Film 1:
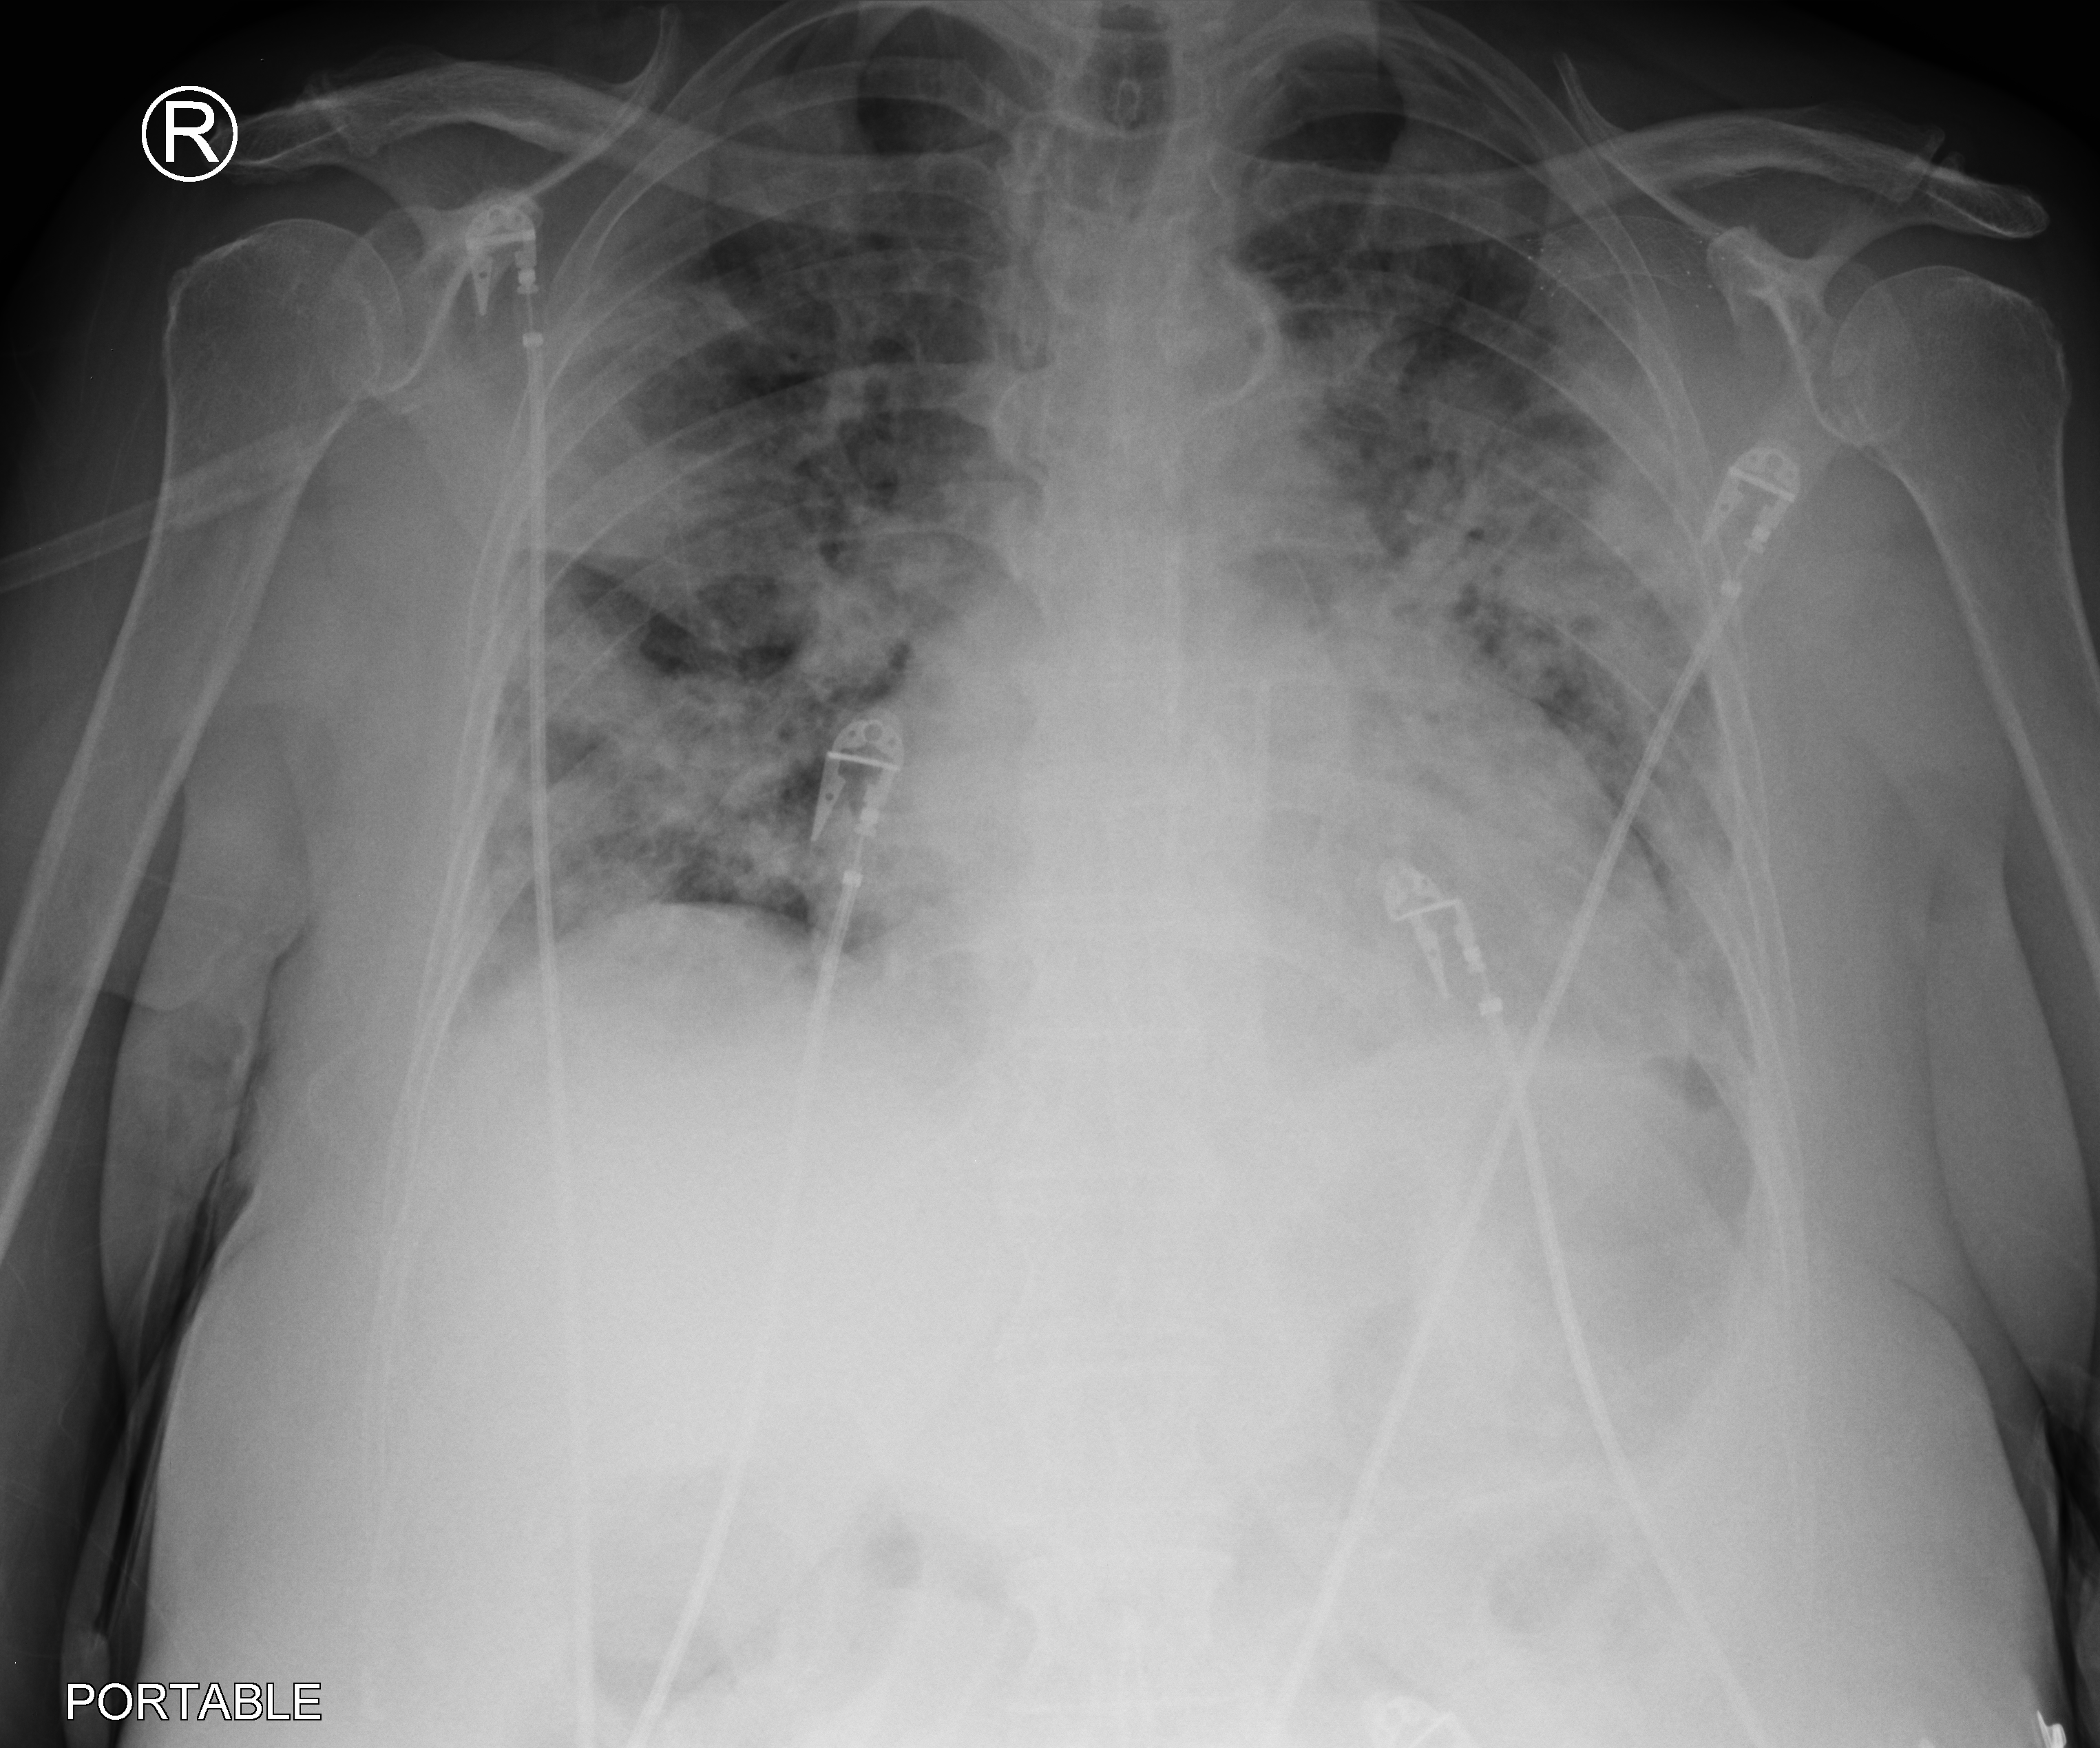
Frontal chest radiograph.
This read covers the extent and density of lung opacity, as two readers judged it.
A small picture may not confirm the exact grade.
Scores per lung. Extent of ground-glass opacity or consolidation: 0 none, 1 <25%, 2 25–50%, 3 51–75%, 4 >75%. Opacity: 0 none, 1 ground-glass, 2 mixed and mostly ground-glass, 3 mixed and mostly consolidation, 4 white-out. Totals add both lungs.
Reader 1: extent right 4, left 4 (total 8); opacity right 3, left 3 (total 6).
Reader 2: extent right 4, left 4 (total 8); opacity right 3, left 3 (total 6).
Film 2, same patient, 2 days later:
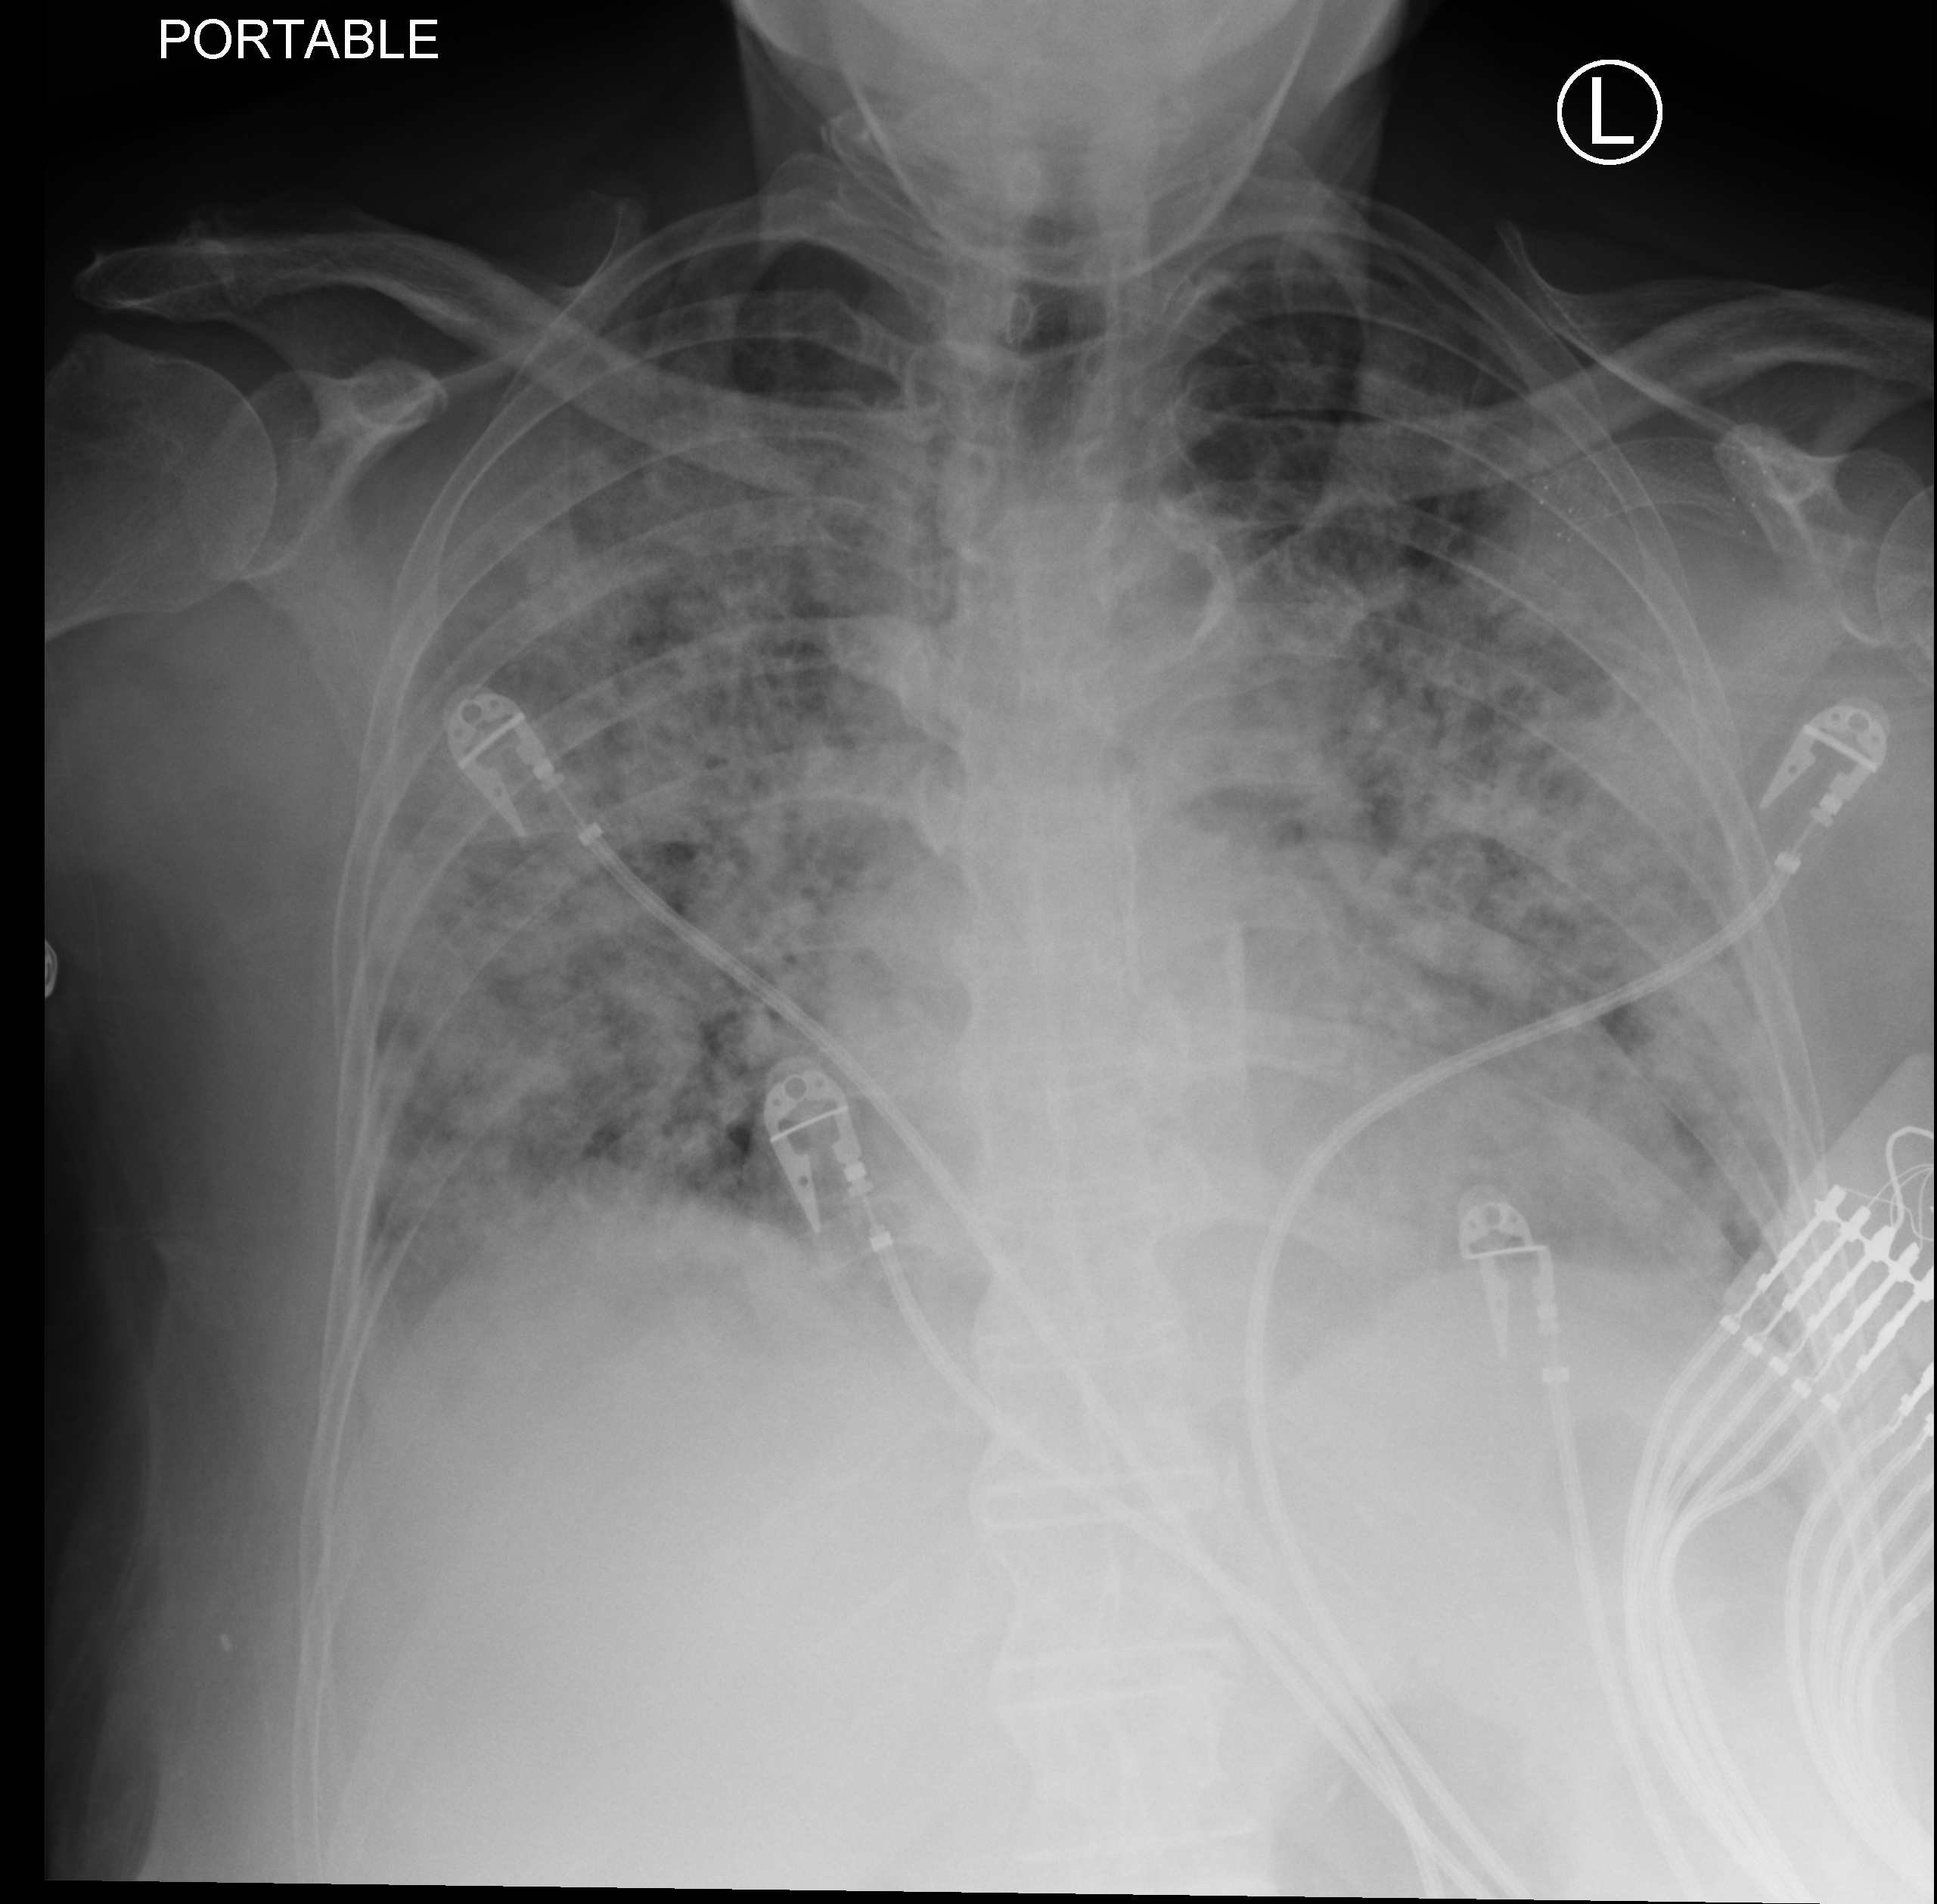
Reader 1: extent right 4, left 4 (total 8); opacity right 4, left 4 (total 8).
Reader 2: extent right 4, left 4 (total 8); opacity right 3, left 3 (total 6).
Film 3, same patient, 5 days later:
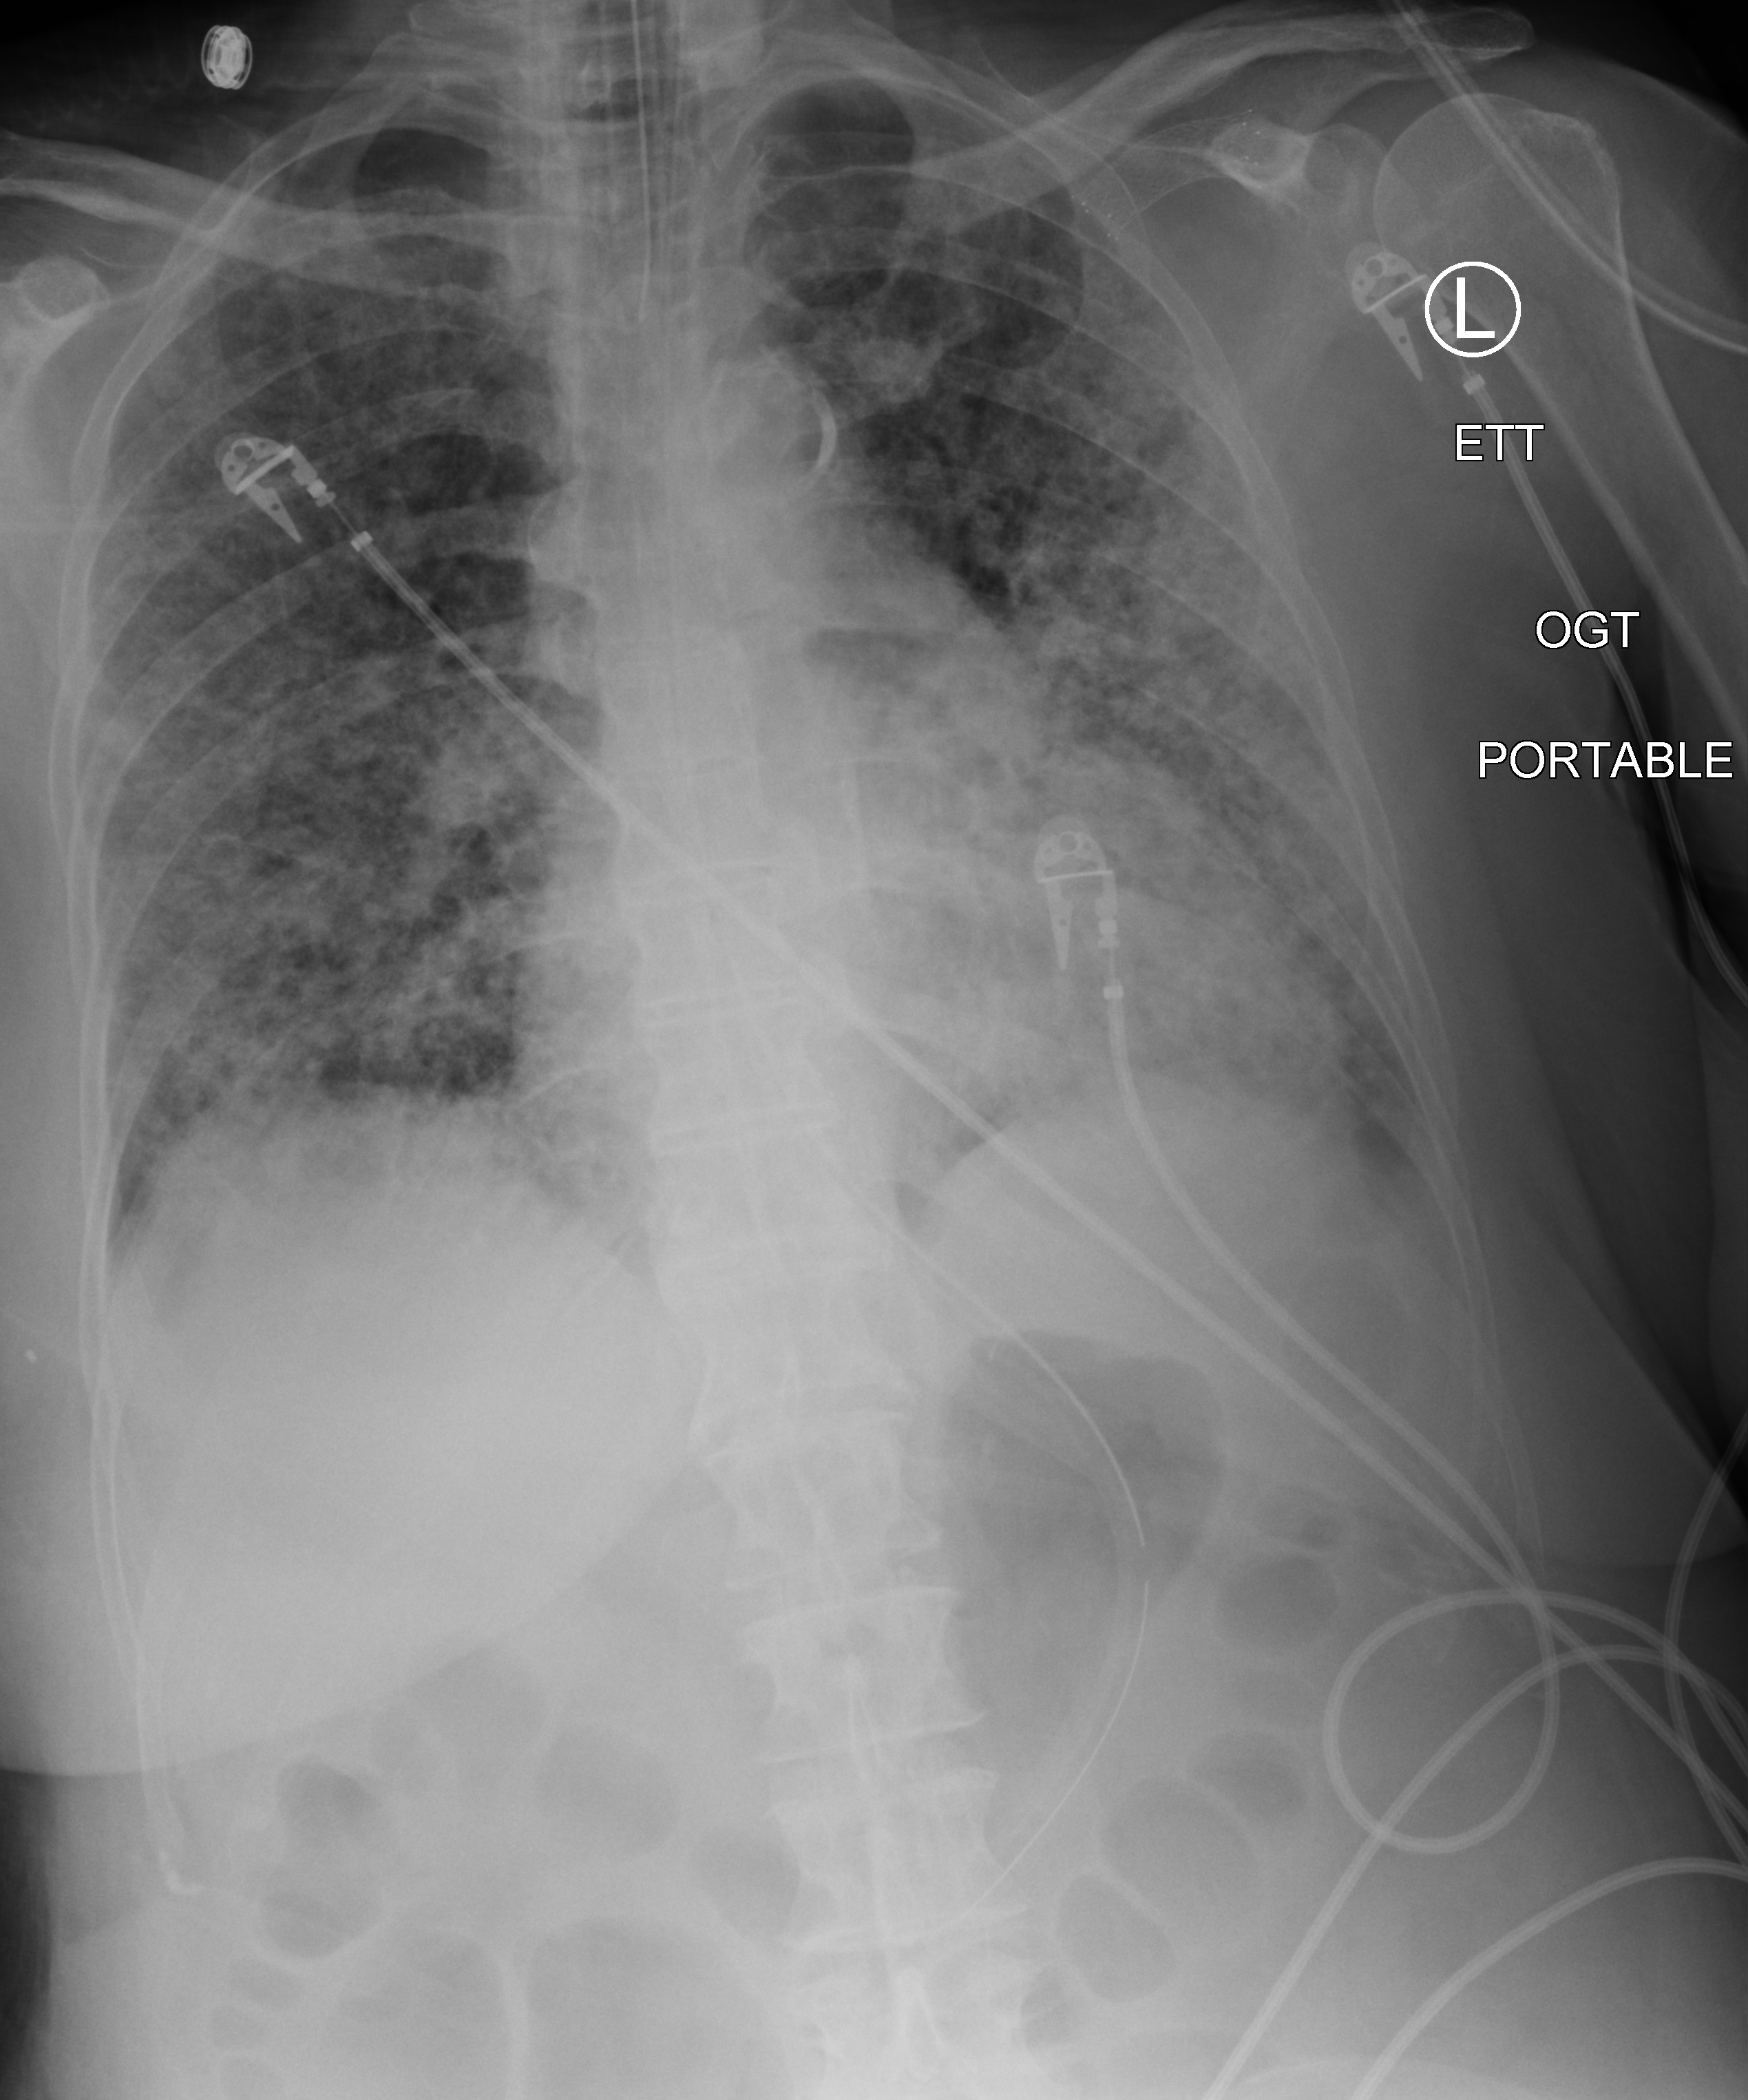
Reader 1: extent right 4, left 4 (total 8); opacity right 3, left 3 (total 6).
Reader 2: extent right 4, left 4 (total 8); opacity right 3, left 3 (total 6).
Mean total extent is 8 of 8 on both the first and the last film.